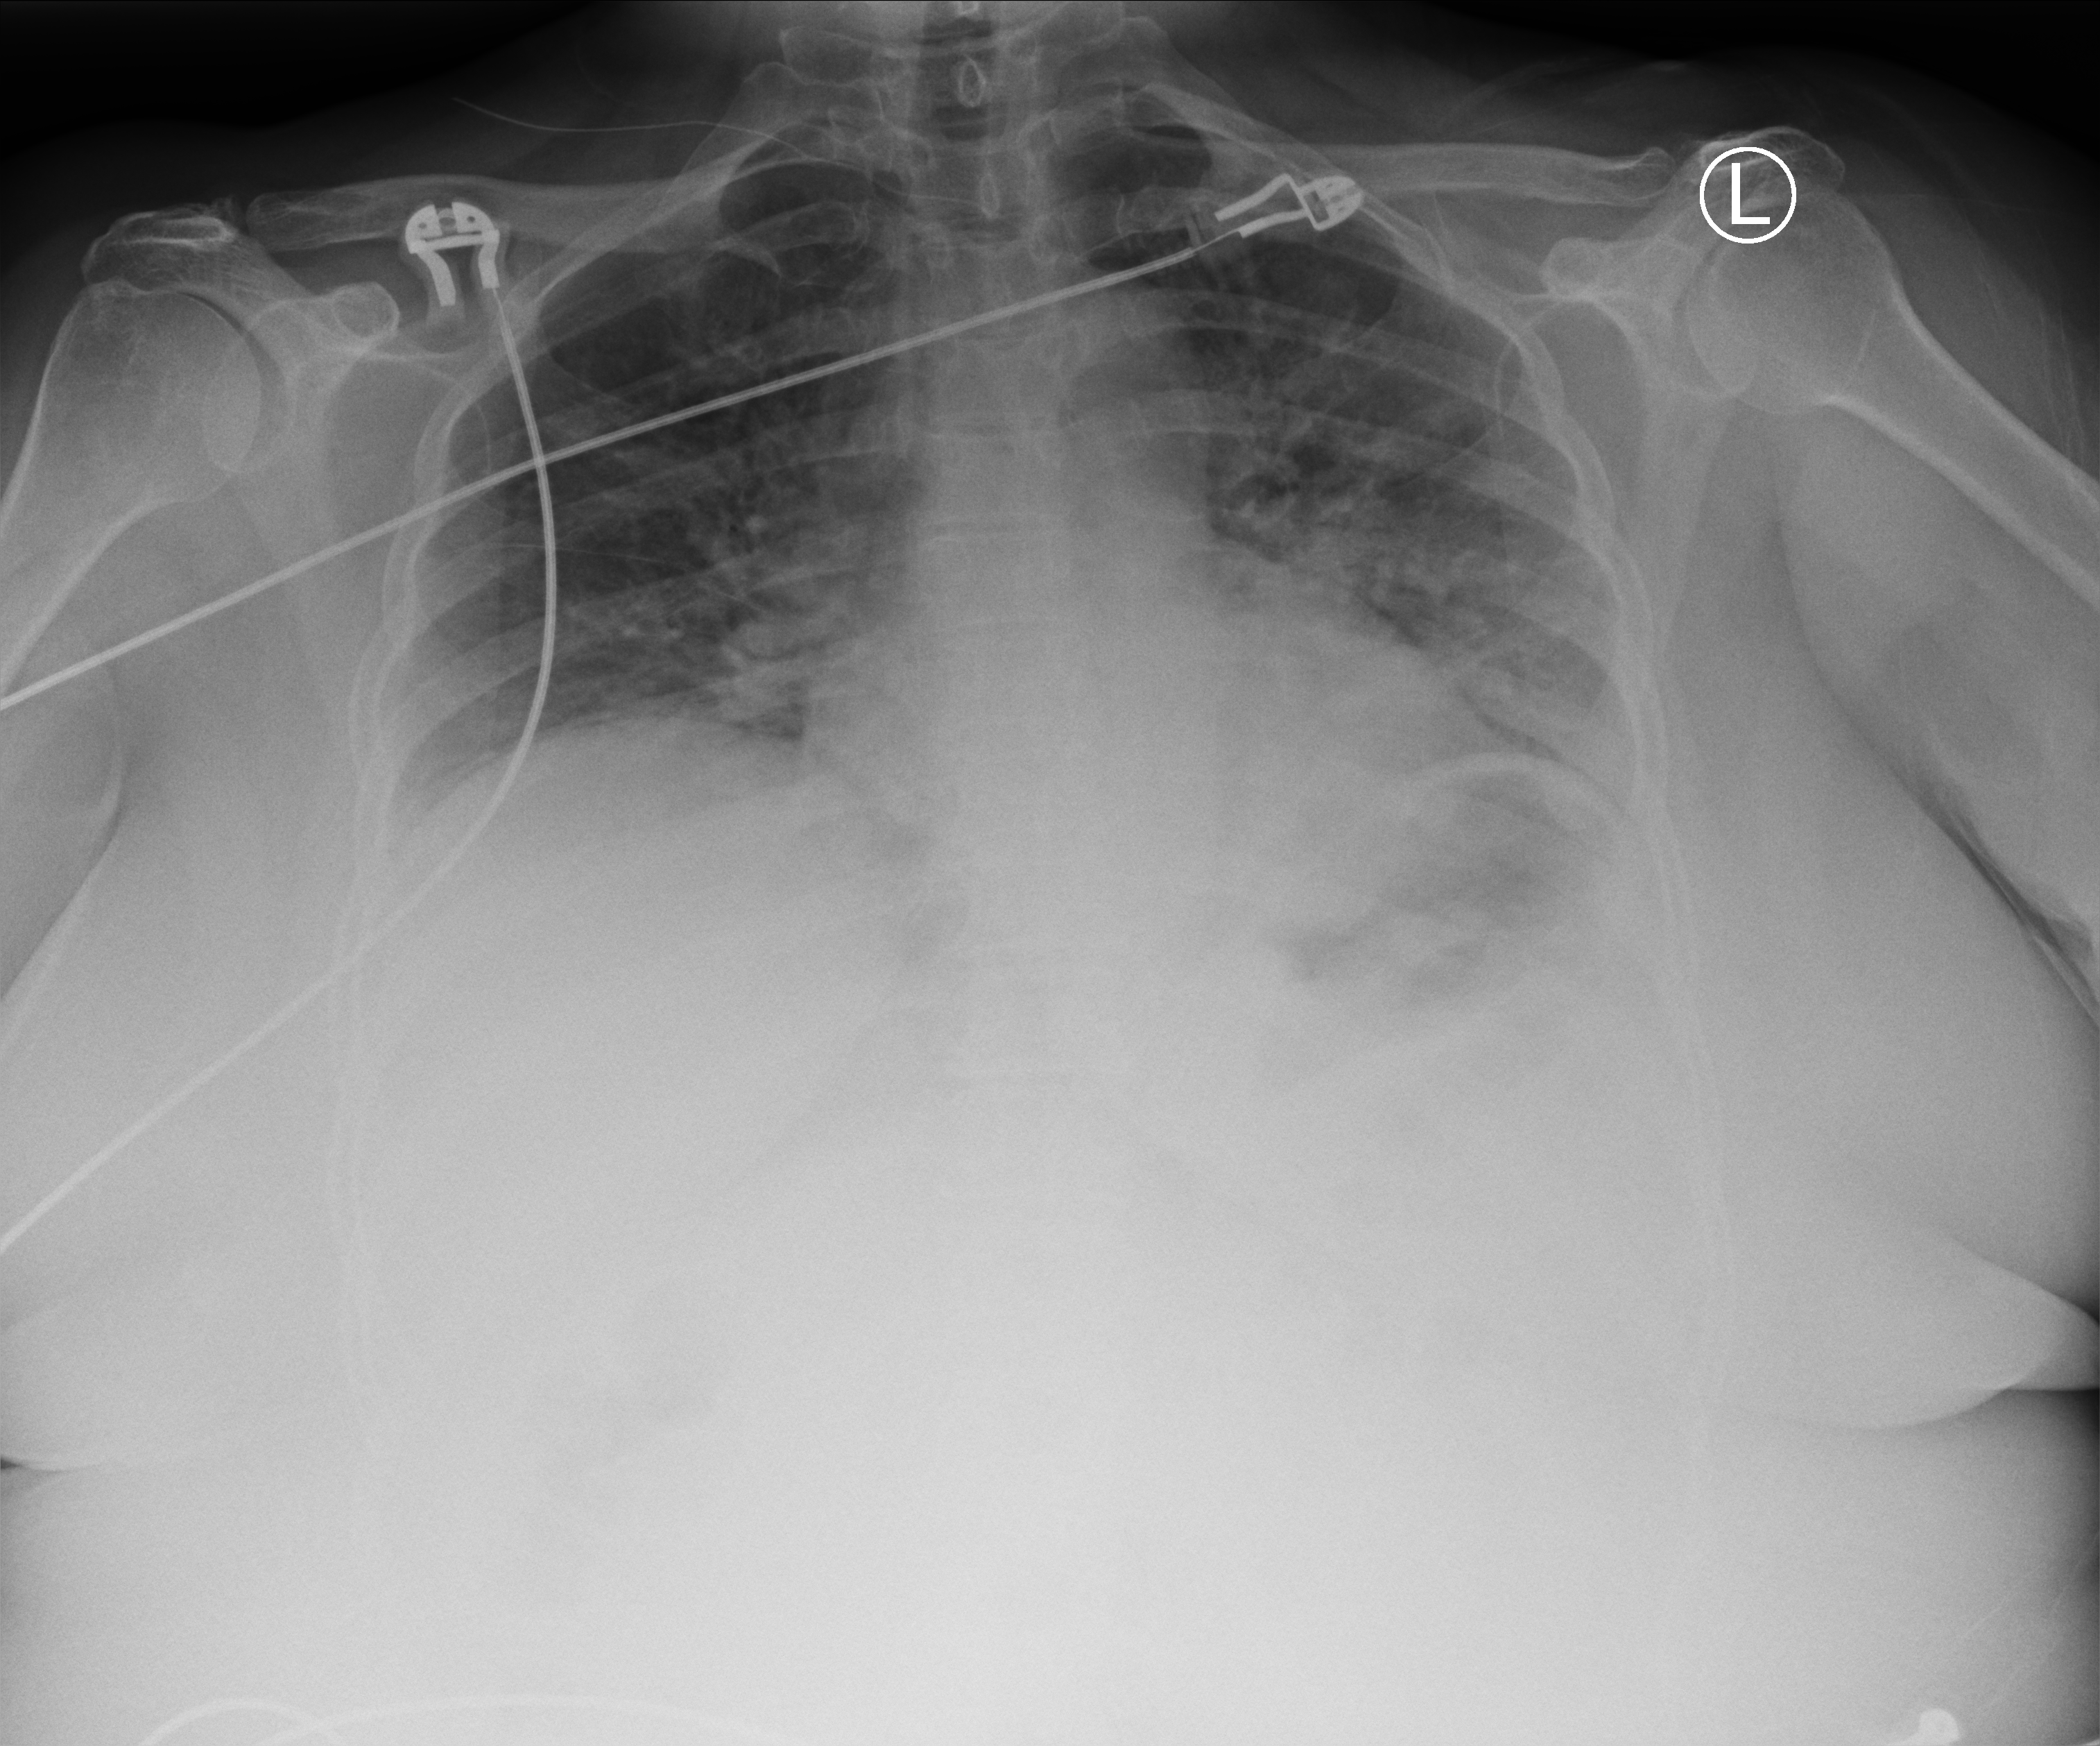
Chest X-ray, frontal view.
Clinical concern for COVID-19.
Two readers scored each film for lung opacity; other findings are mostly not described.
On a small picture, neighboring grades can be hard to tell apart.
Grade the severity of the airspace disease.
Right lung: mixed opacity, mostly ground-glass, involving up to 50% (readers differ). Left lung: mixed opacity, mostly ground-glass, involving 51–100% (readers differ).